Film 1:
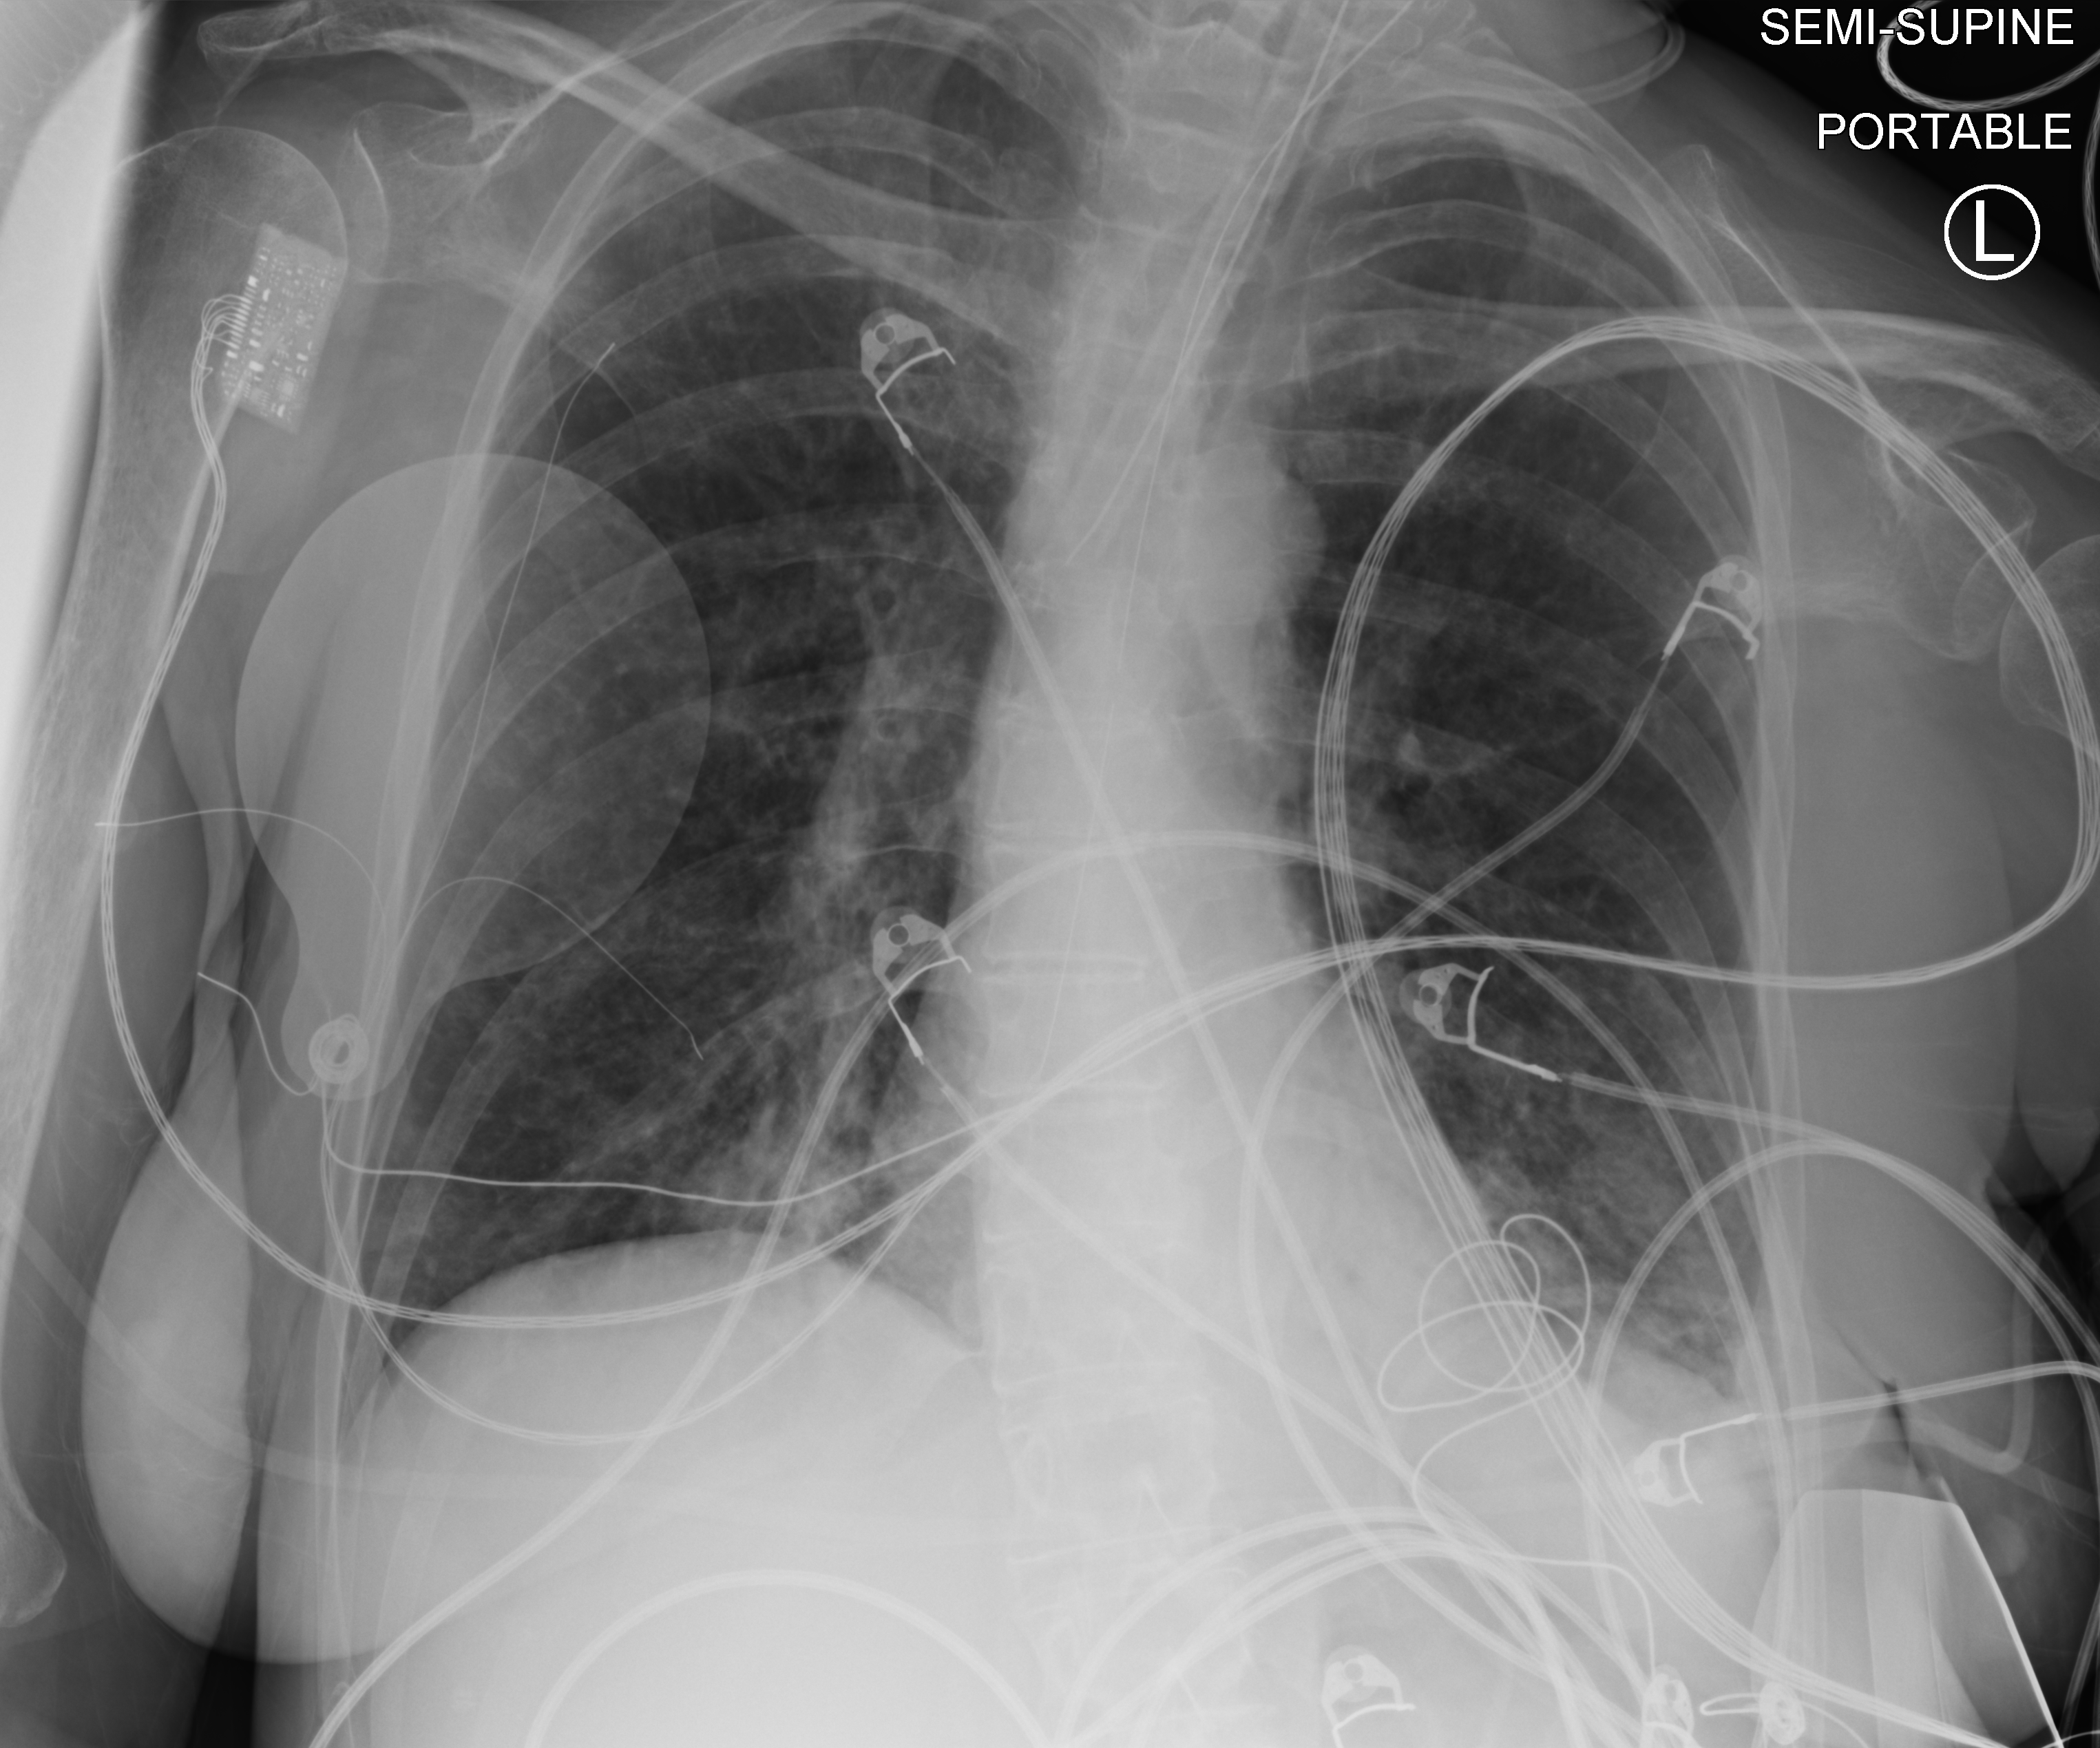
Chest X-ray, frontal view.
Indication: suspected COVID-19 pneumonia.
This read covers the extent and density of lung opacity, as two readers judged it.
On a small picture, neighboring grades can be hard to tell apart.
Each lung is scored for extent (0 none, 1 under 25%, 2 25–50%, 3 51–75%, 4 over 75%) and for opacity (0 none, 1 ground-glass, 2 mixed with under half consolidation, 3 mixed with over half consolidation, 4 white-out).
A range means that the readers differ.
Right lung extent 1, opacity 2; left lung extent 1, opacity 1–2. Mean totals: extent 2 of 8, opacity 3.5 of 8.
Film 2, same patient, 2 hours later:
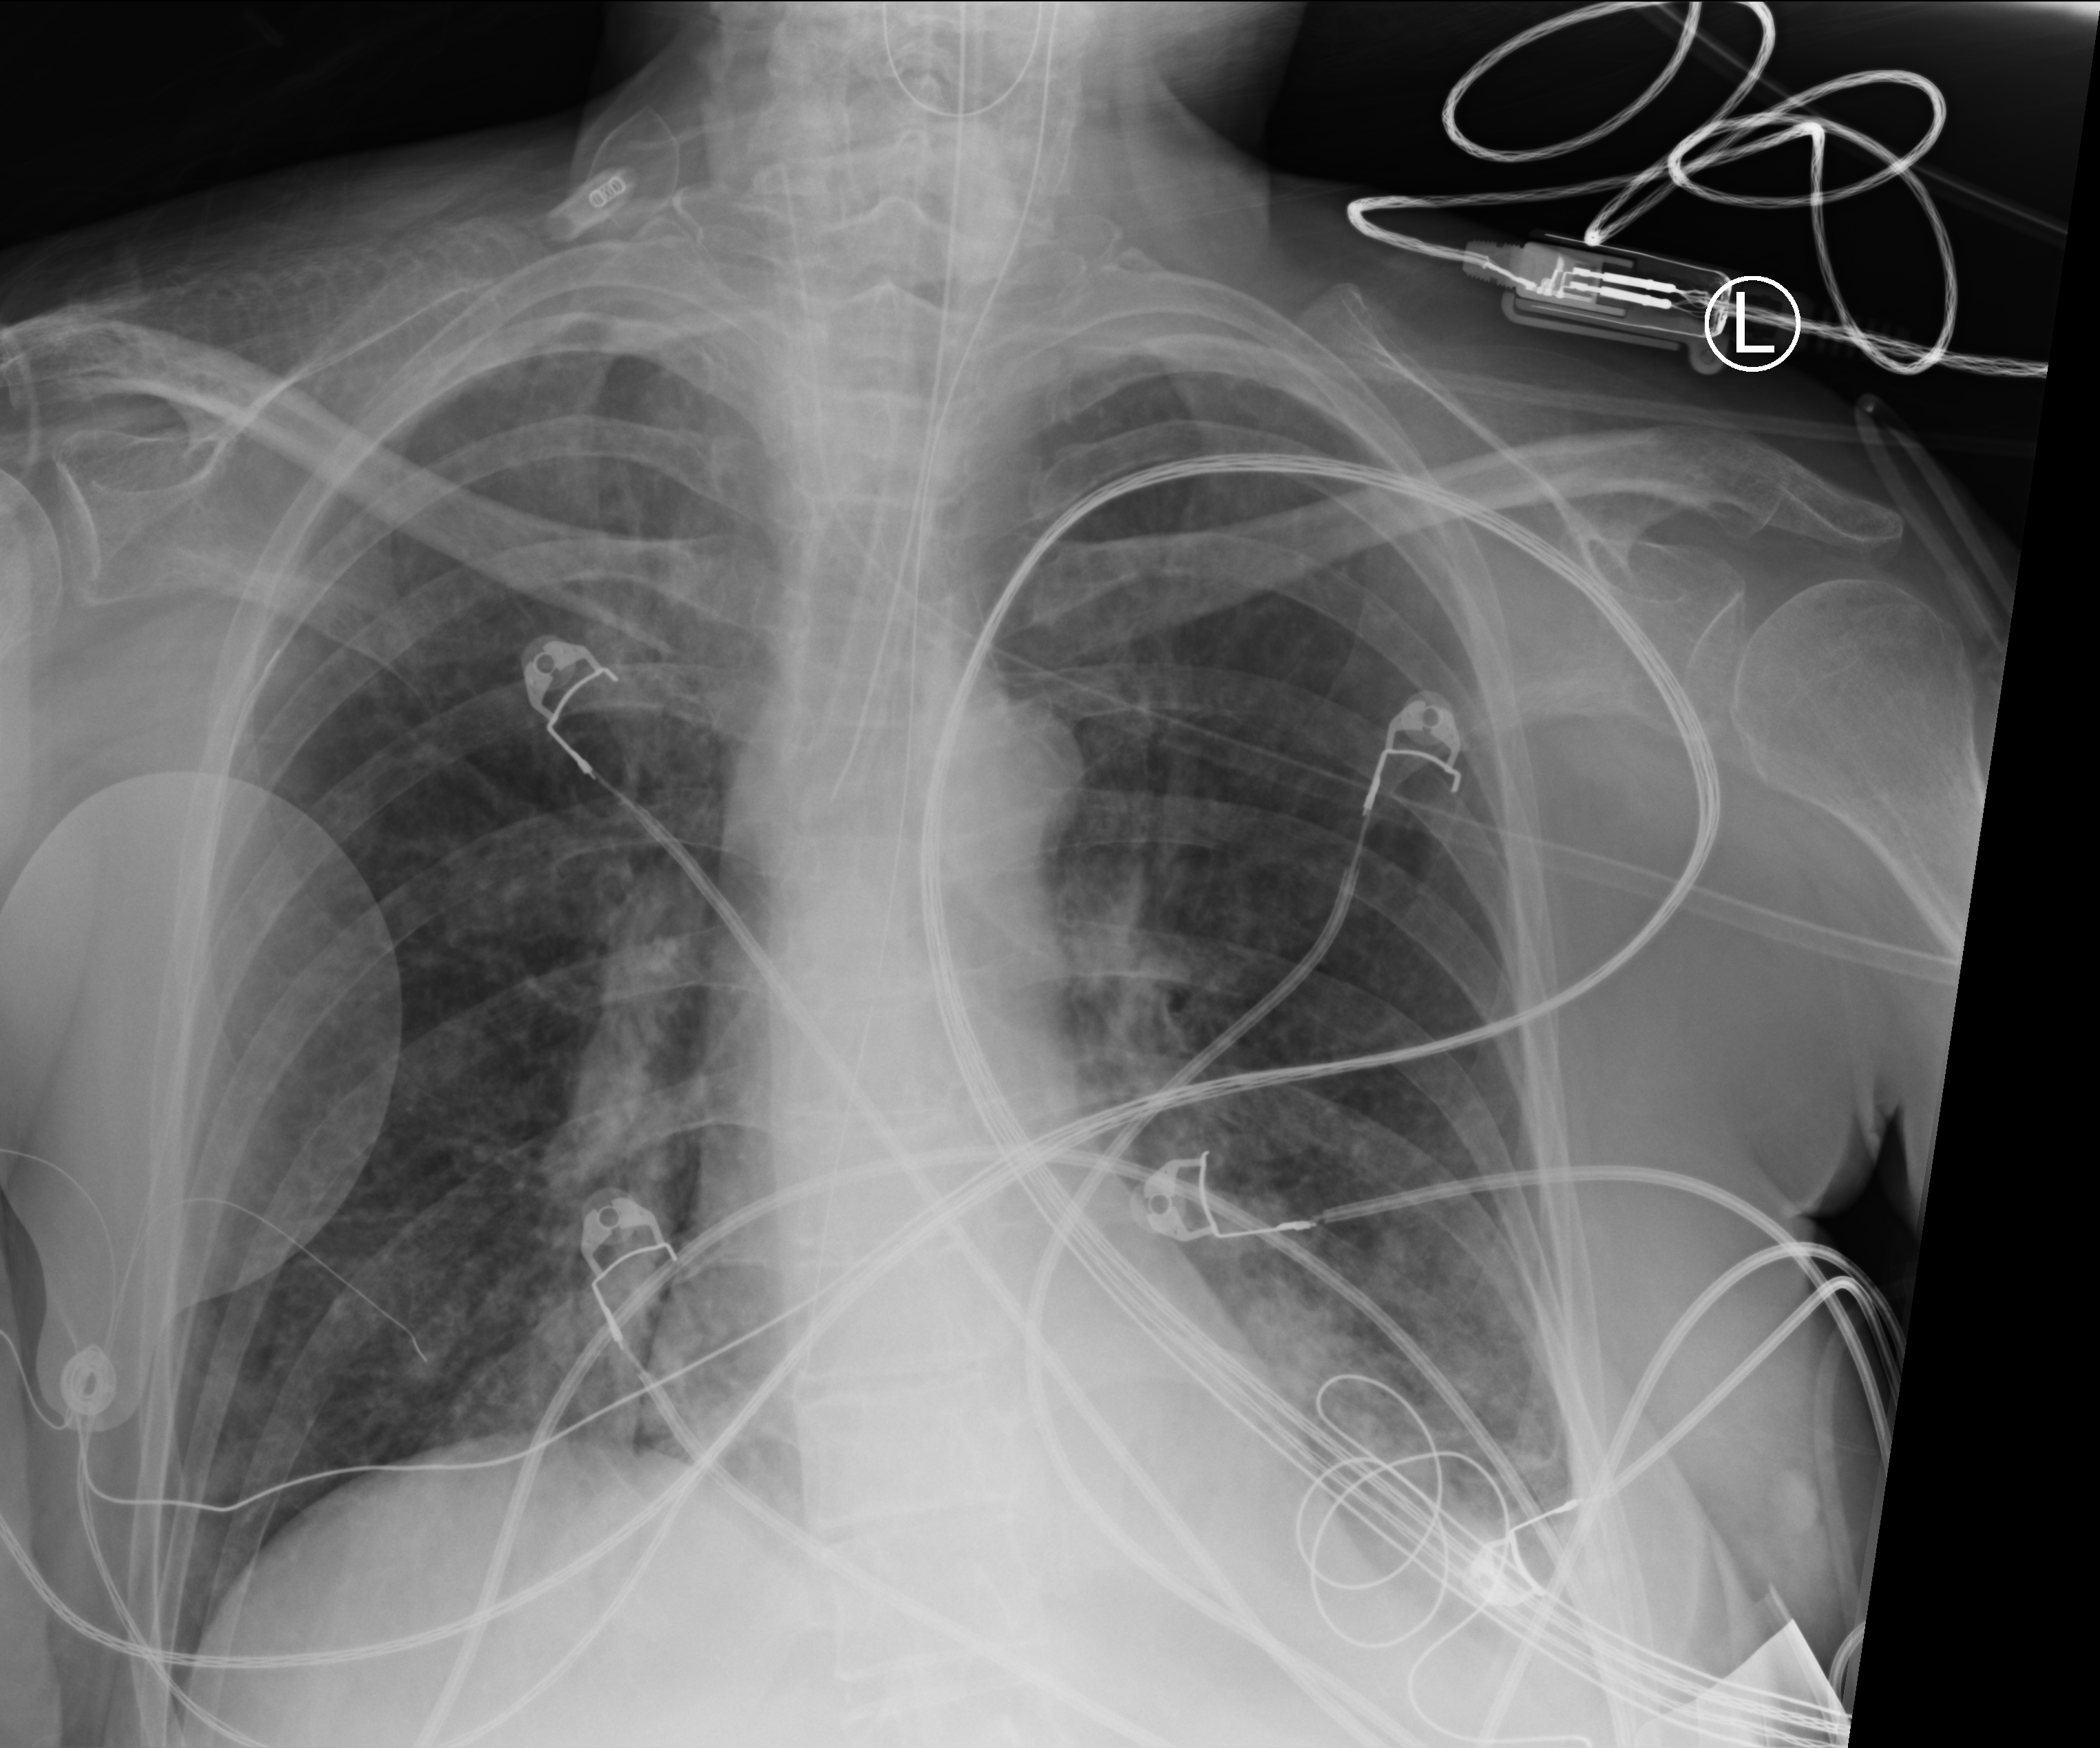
Right lung extent 1, opacity 2; left lung extent 1–2, opacity 2. Mean totals: extent 2.5 of 8, opacity 4 of 8.
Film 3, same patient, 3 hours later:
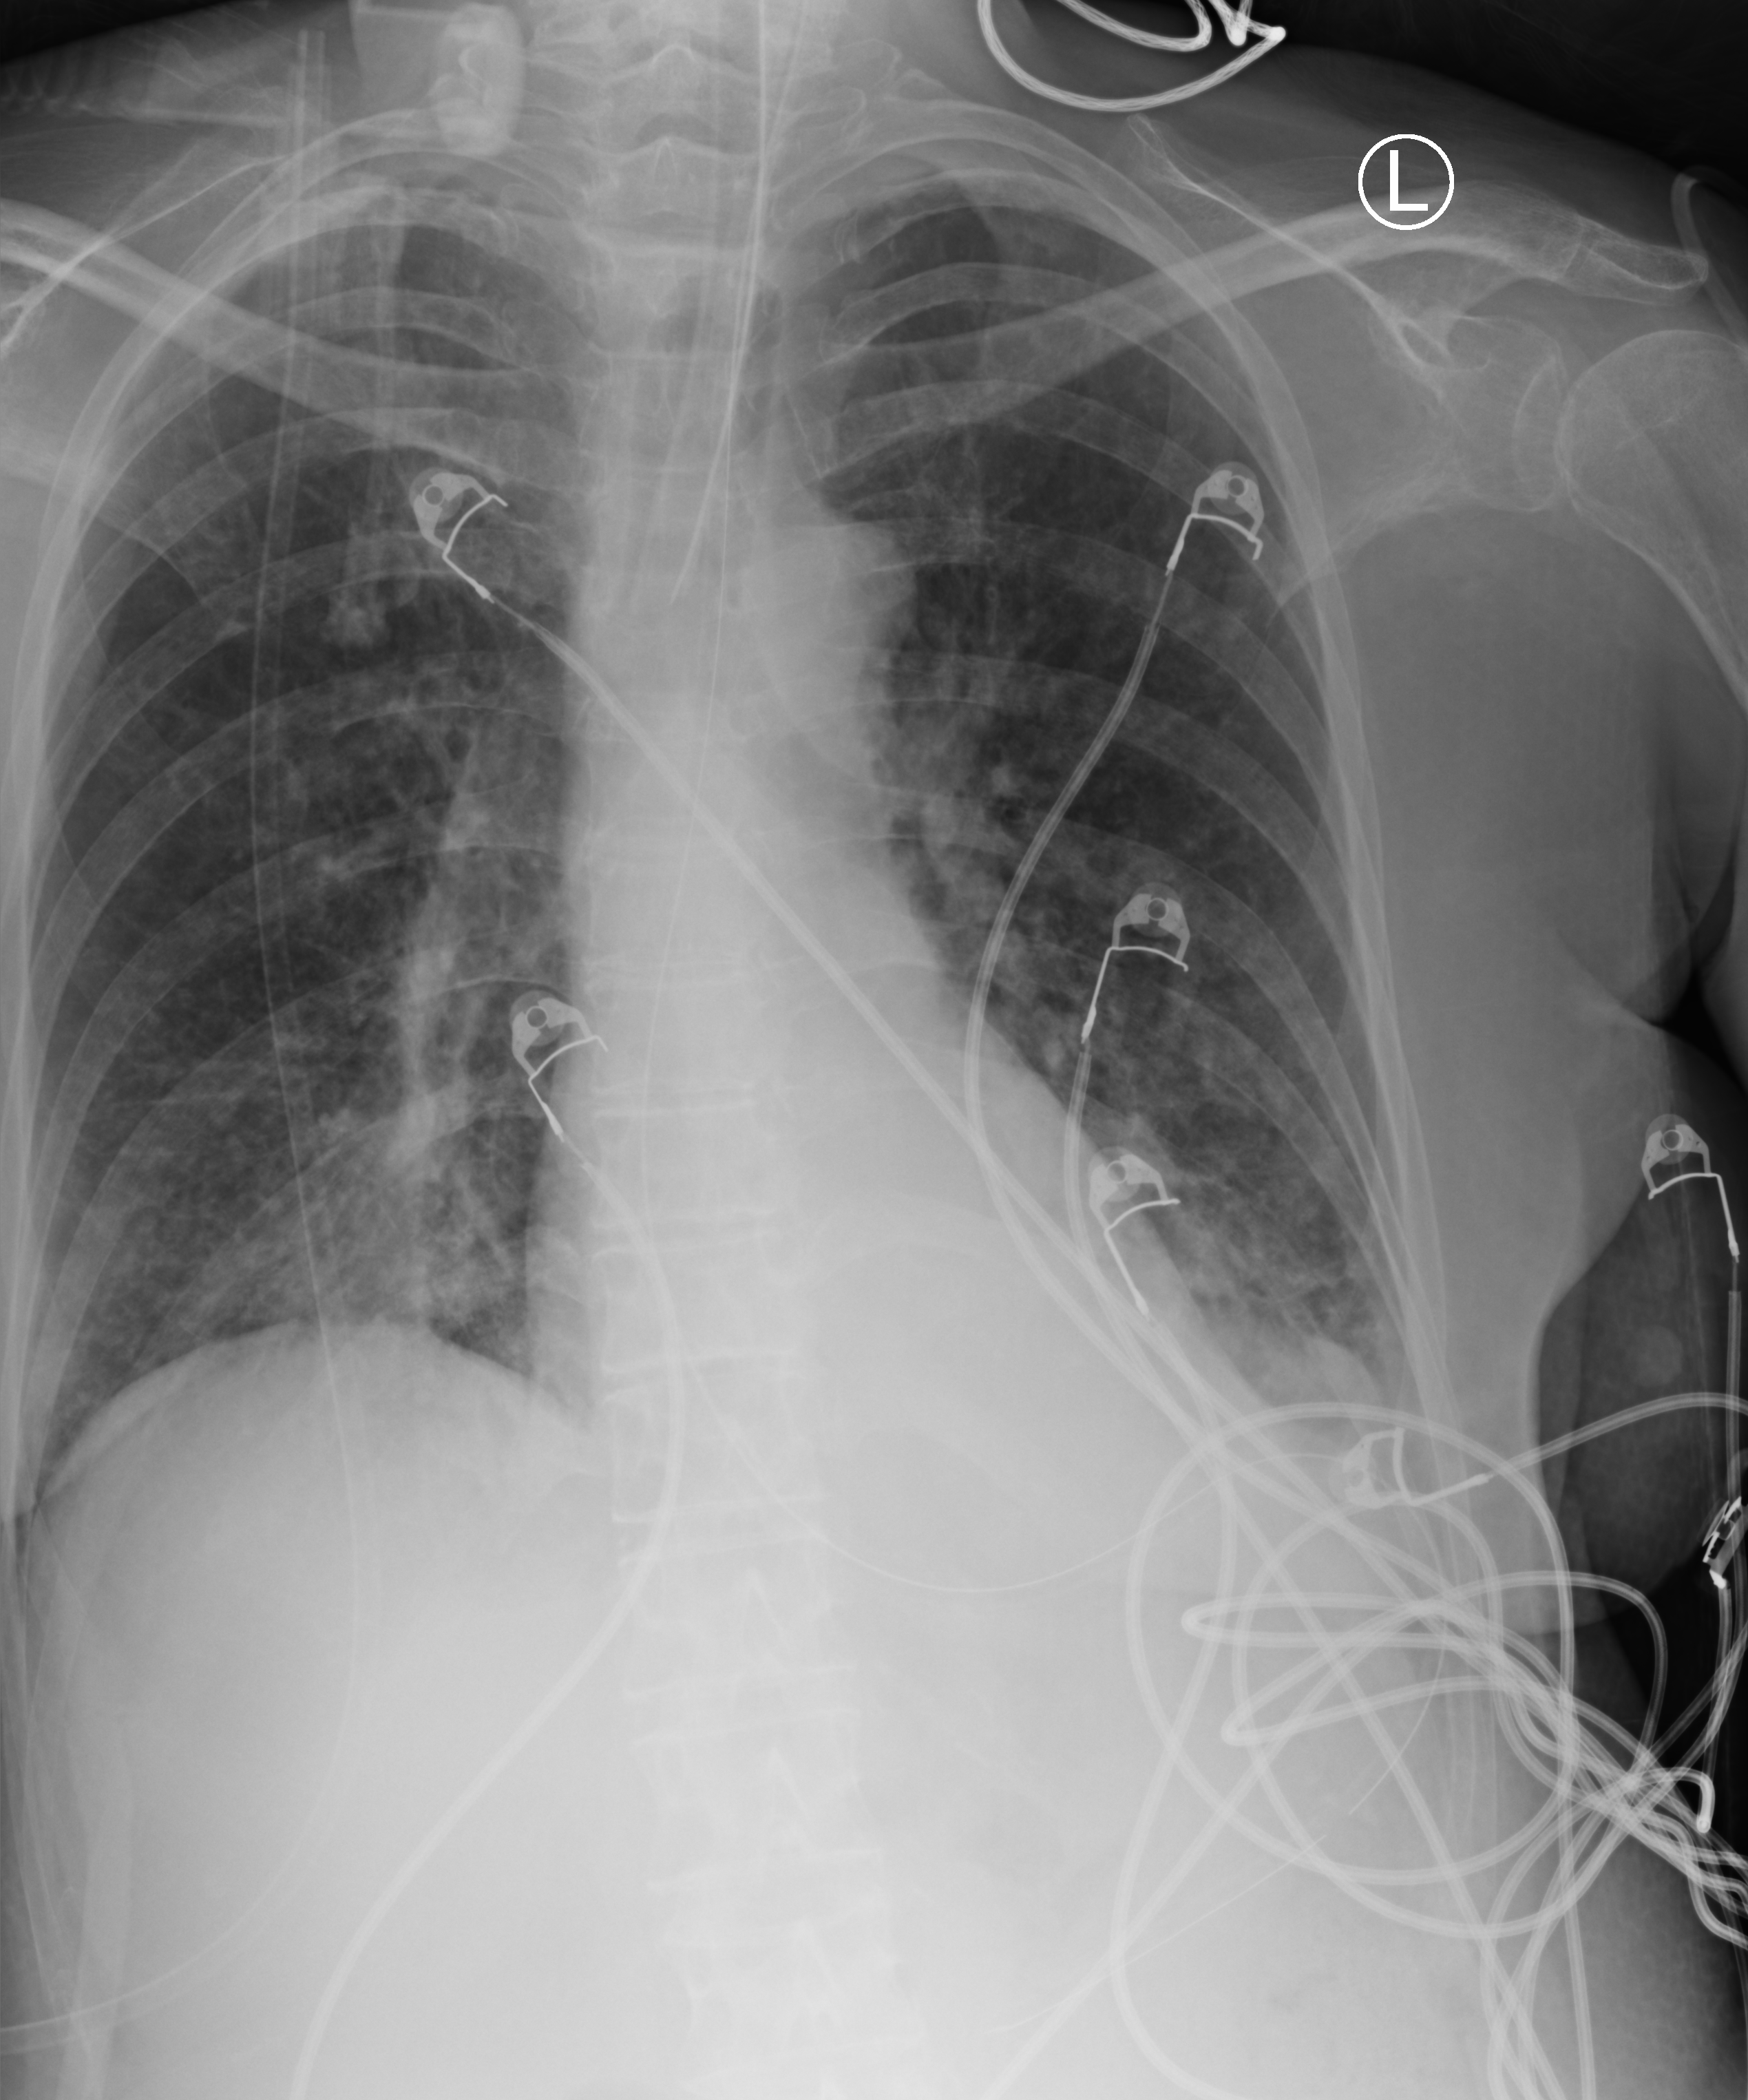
Right lung extent 1, opacity 2; left lung extent 1–2, opacity 2. Mean totals: extent 2.5 of 8, opacity 4 of 8.
From the first film to the last, mean total extent rose from 2 to 2.5 of 8.